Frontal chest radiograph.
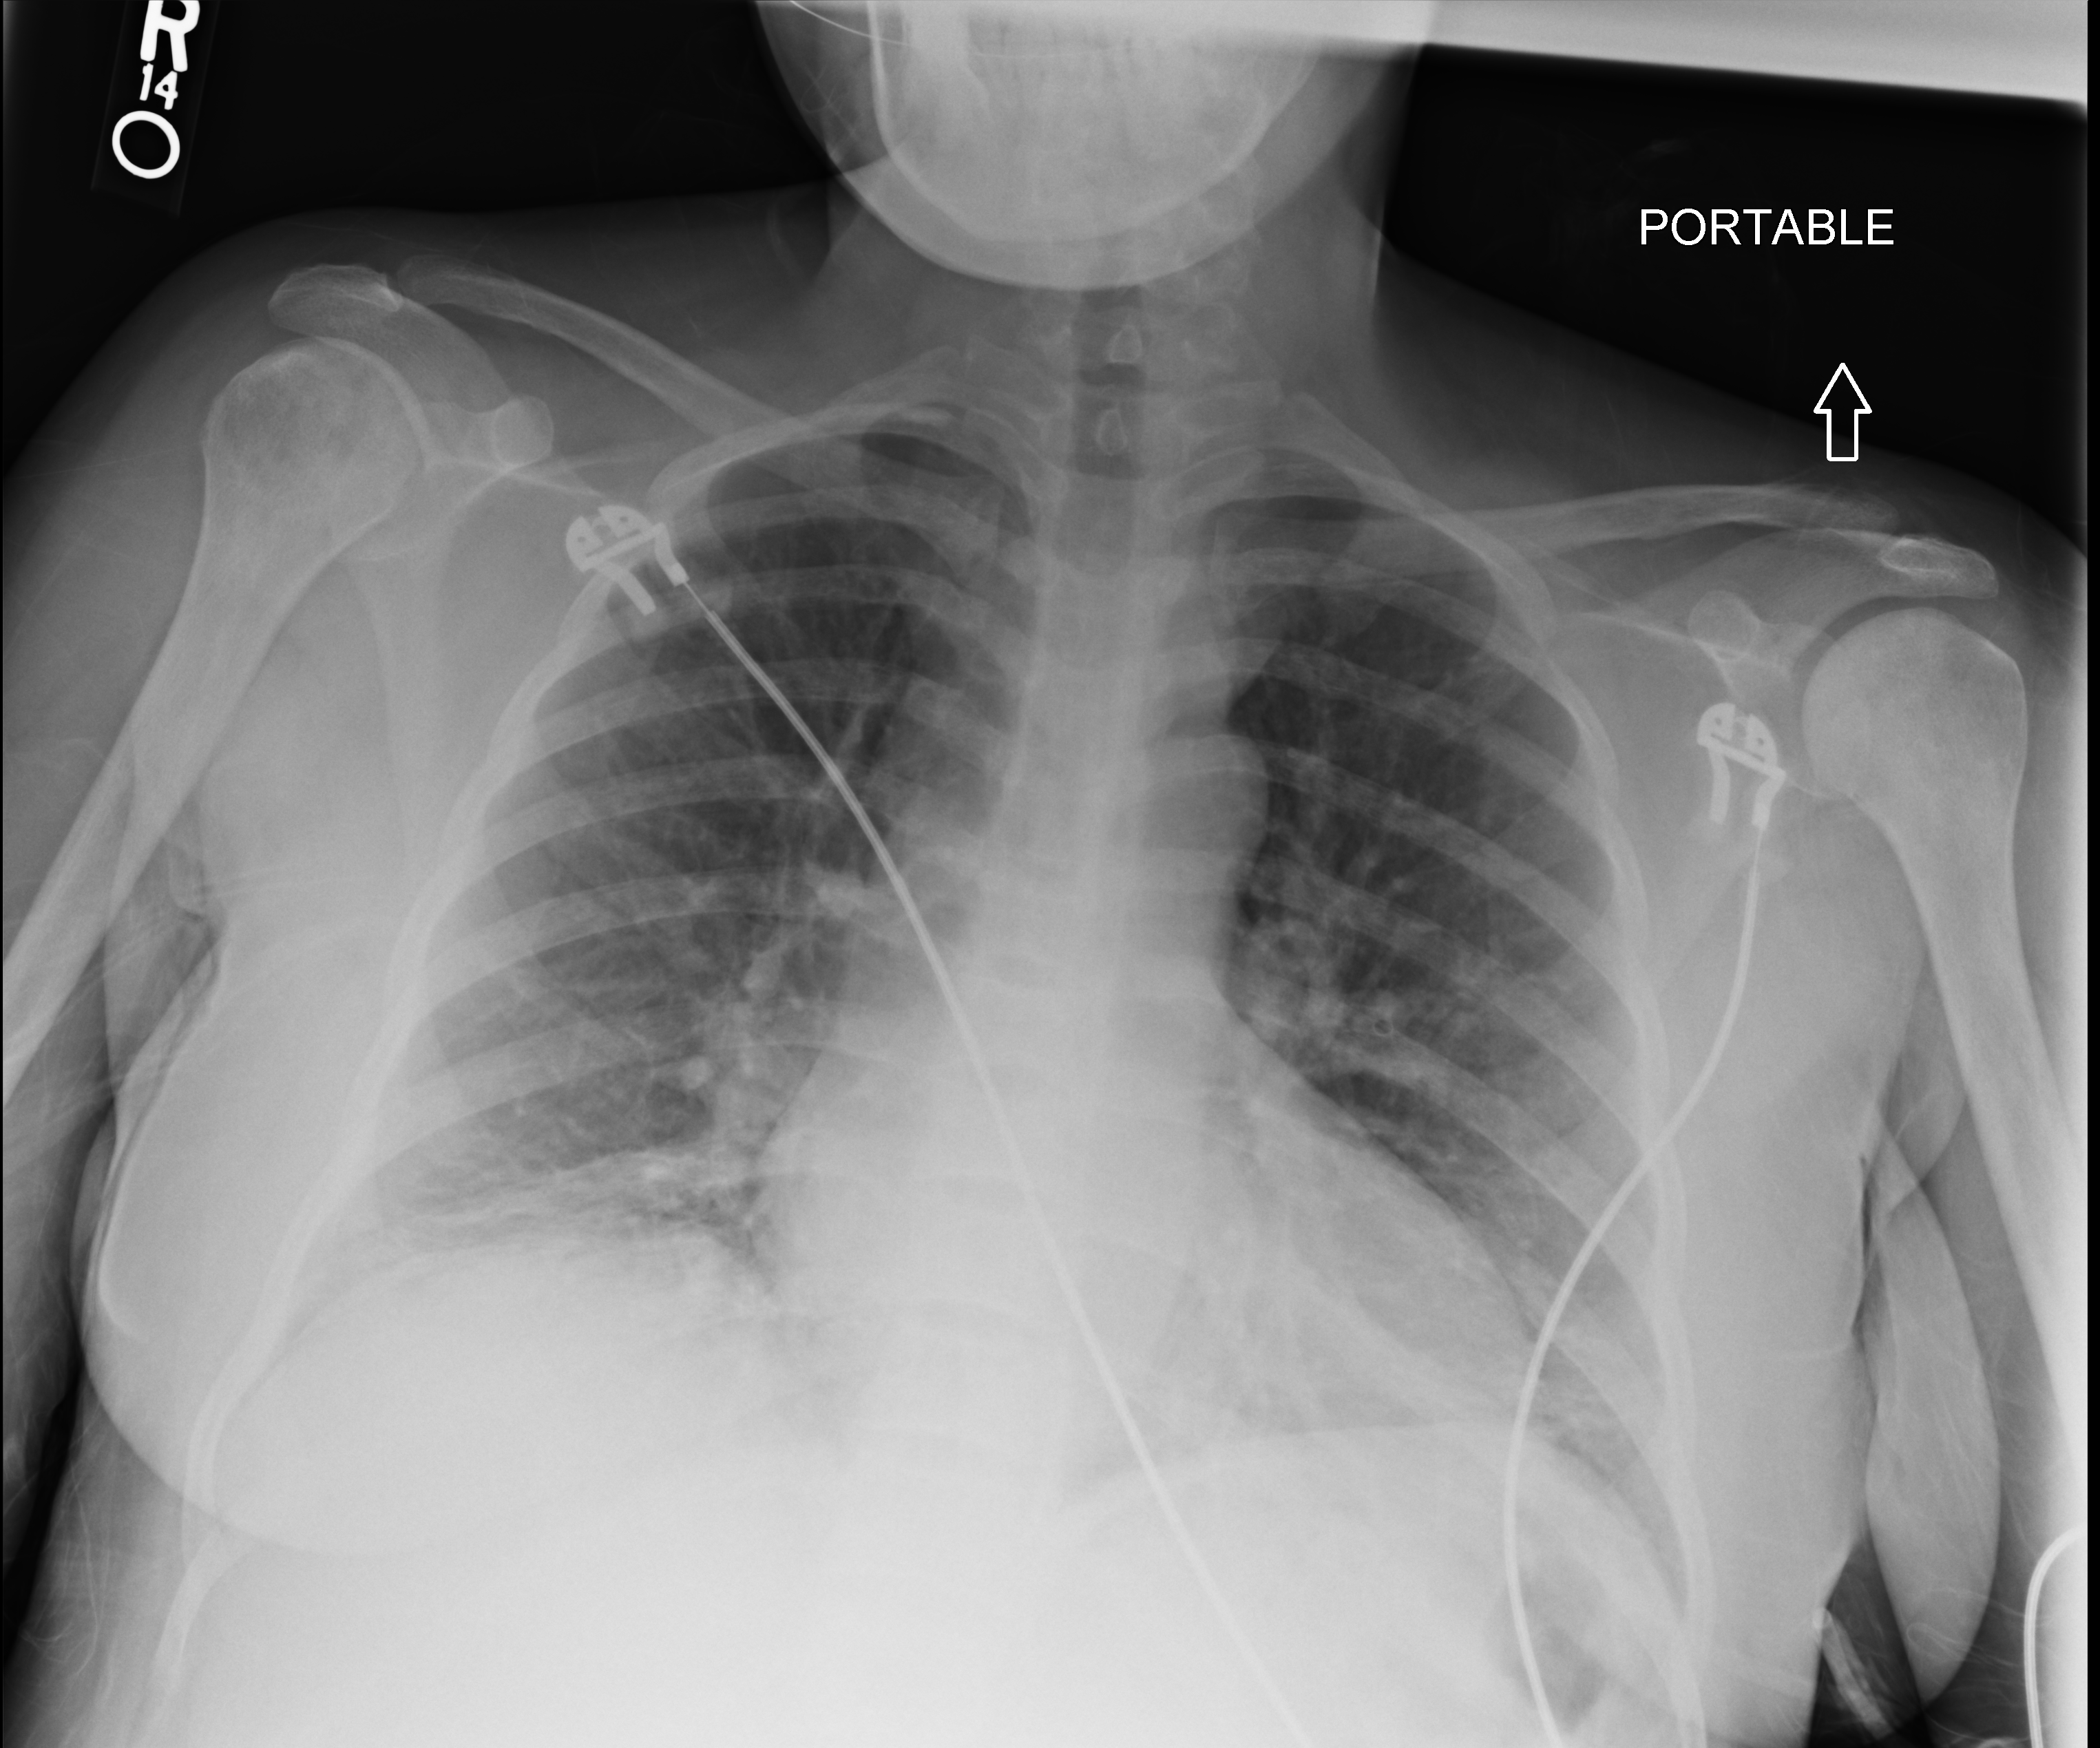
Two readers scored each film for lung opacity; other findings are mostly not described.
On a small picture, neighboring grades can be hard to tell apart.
Right lung: clear. Left lung: clear to one reader; ground-glass opacity involving under 25% to the other.
Note: small bilateral pleural effusions.